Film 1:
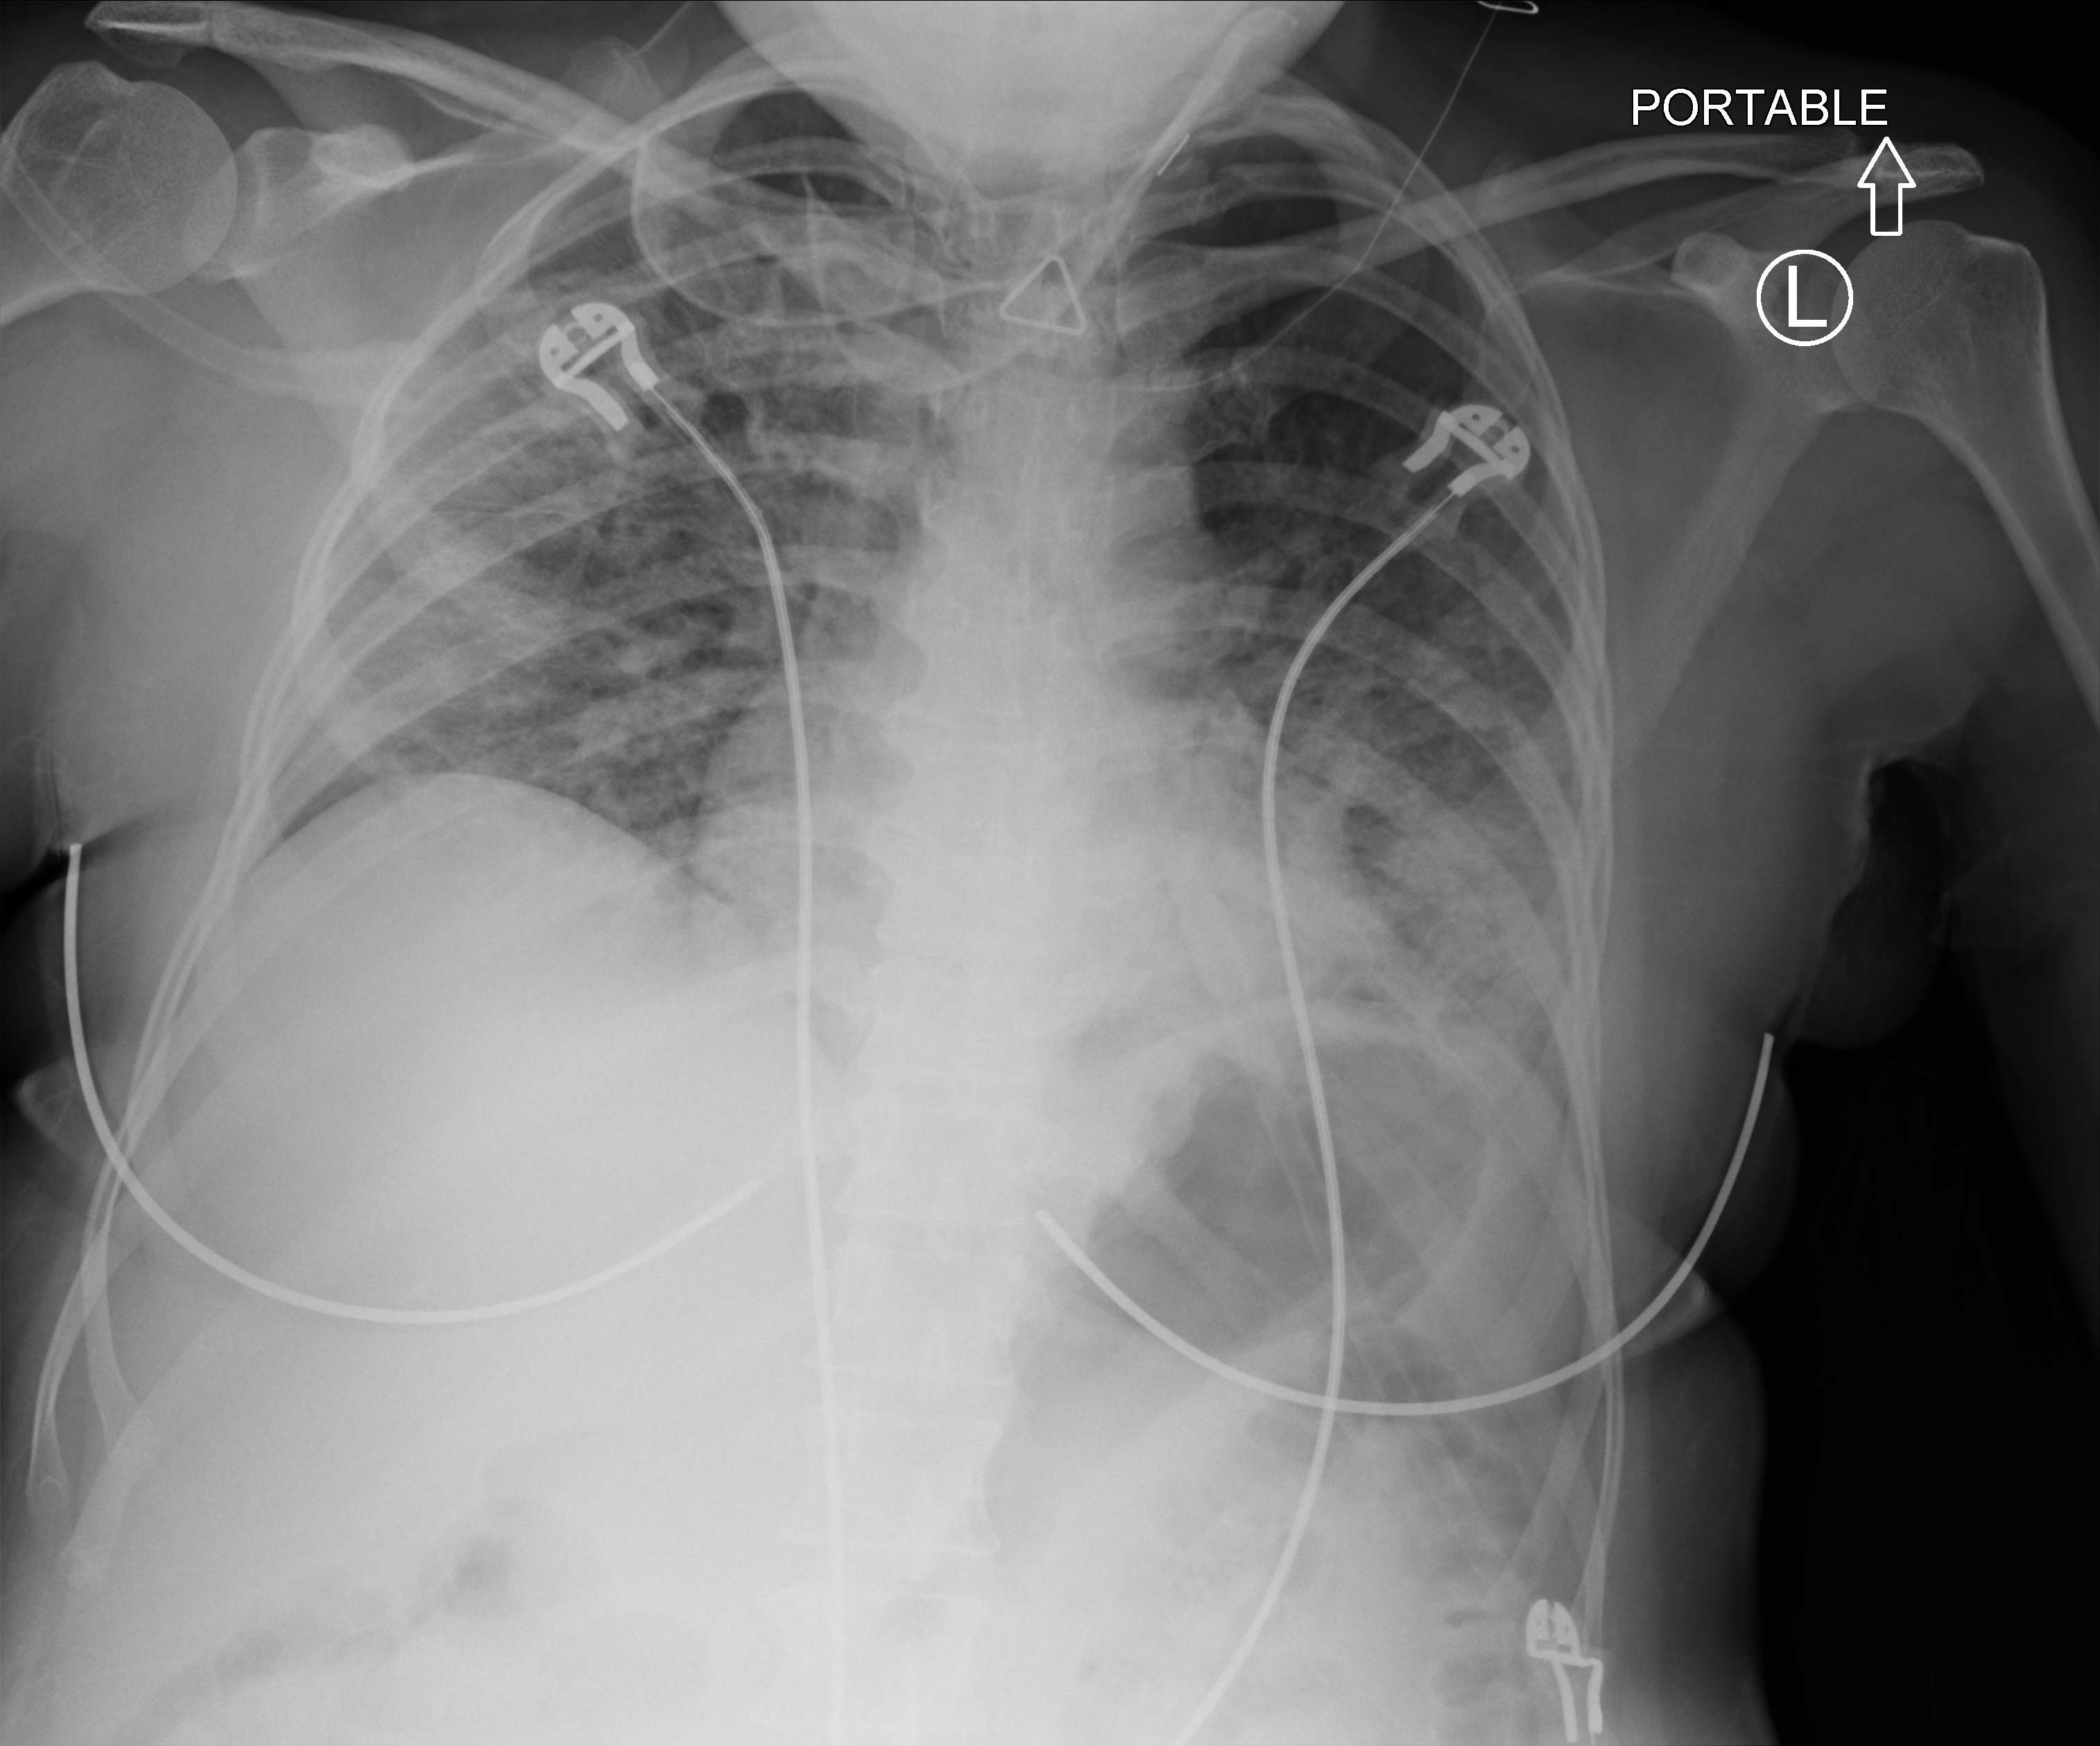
Frontal chest film.
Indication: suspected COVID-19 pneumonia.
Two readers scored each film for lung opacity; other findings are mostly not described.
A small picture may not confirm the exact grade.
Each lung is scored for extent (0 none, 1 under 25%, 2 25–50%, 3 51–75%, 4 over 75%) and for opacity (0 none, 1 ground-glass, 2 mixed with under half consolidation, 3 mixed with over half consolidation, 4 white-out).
Reader 1: extent right 4, left 3 (total 7); opacity right 2, left 3 (total 5).
Reader 2: extent right 4, left 2 (total 6); opacity right 2, left 3 (total 5).
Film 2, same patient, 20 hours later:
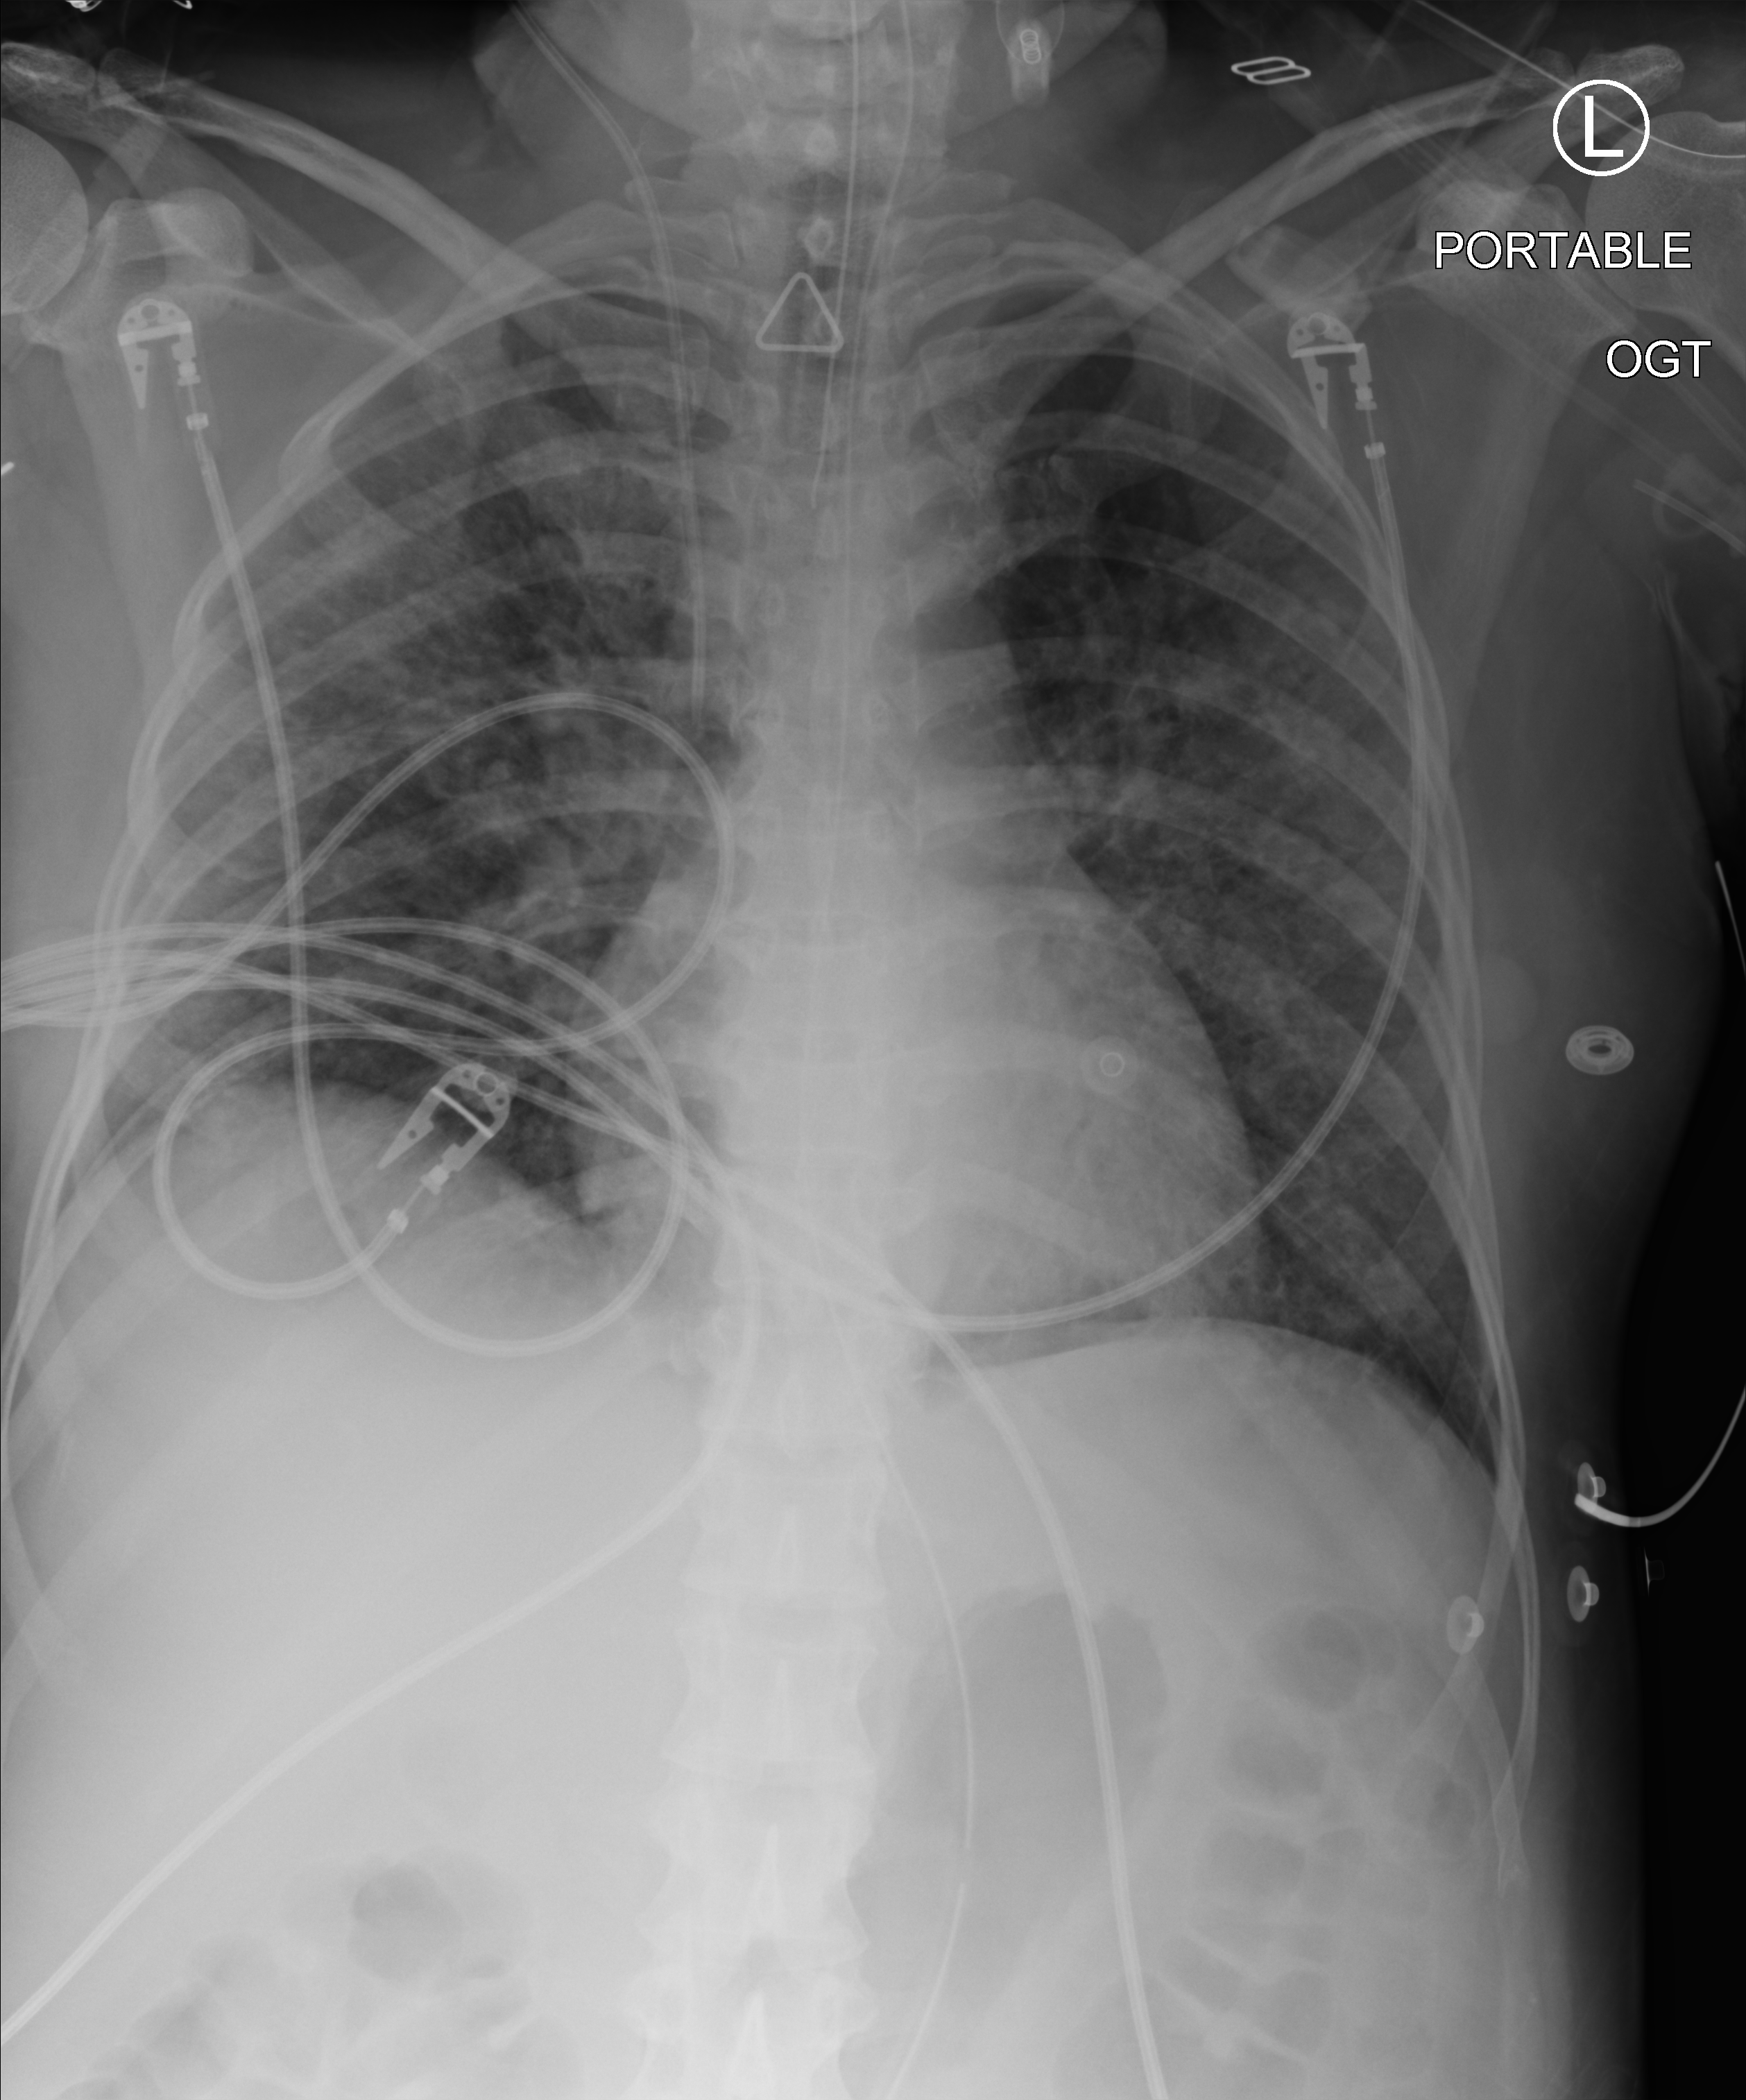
Reader 1: extent right 4, left 3 (total 7); opacity right 1, left 1 (total 2).
Reader 2: extent right 4, left 3 (total 7); opacity right 1, left 1 (total 2).
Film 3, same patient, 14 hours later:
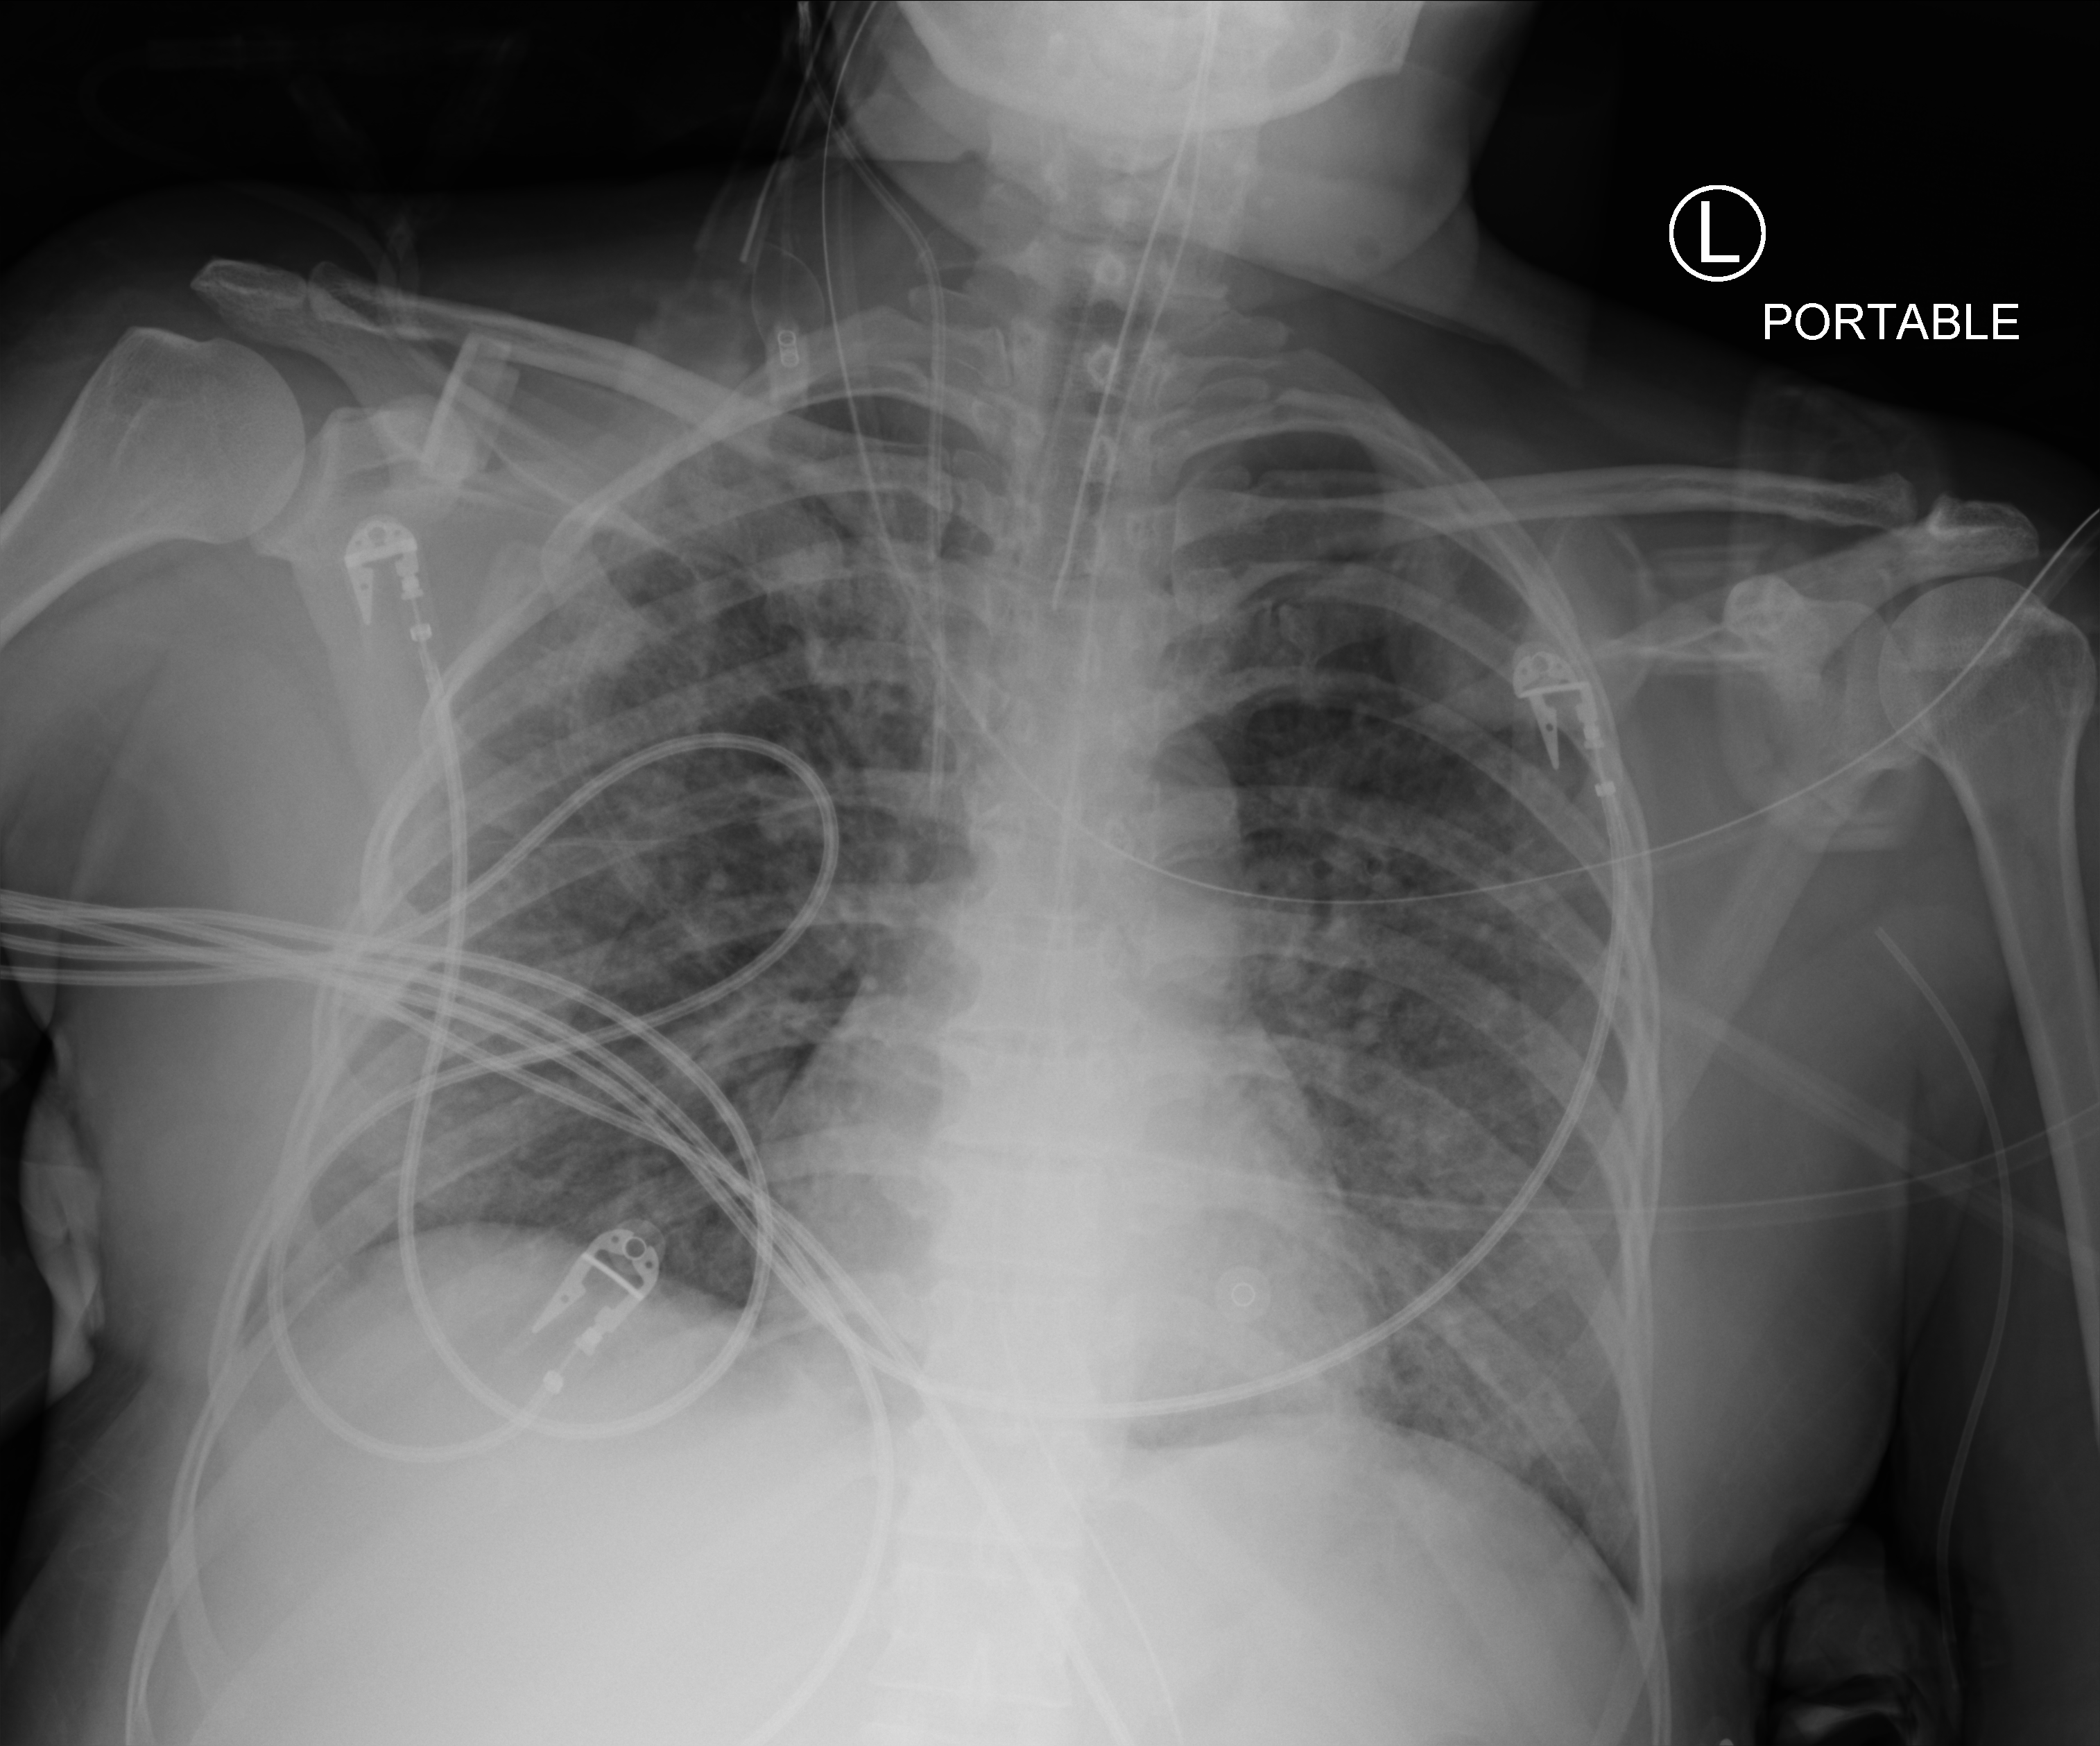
Reader 1: extent right 4, left 3 (total 7); opacity right 1, left 1 (total 2).
Reader 2: extent right 4, left 3 (total 7); opacity right 1, left 2 (total 3).
From the first film to the last, mean total extent rose from 6.5 to 7 of 8.